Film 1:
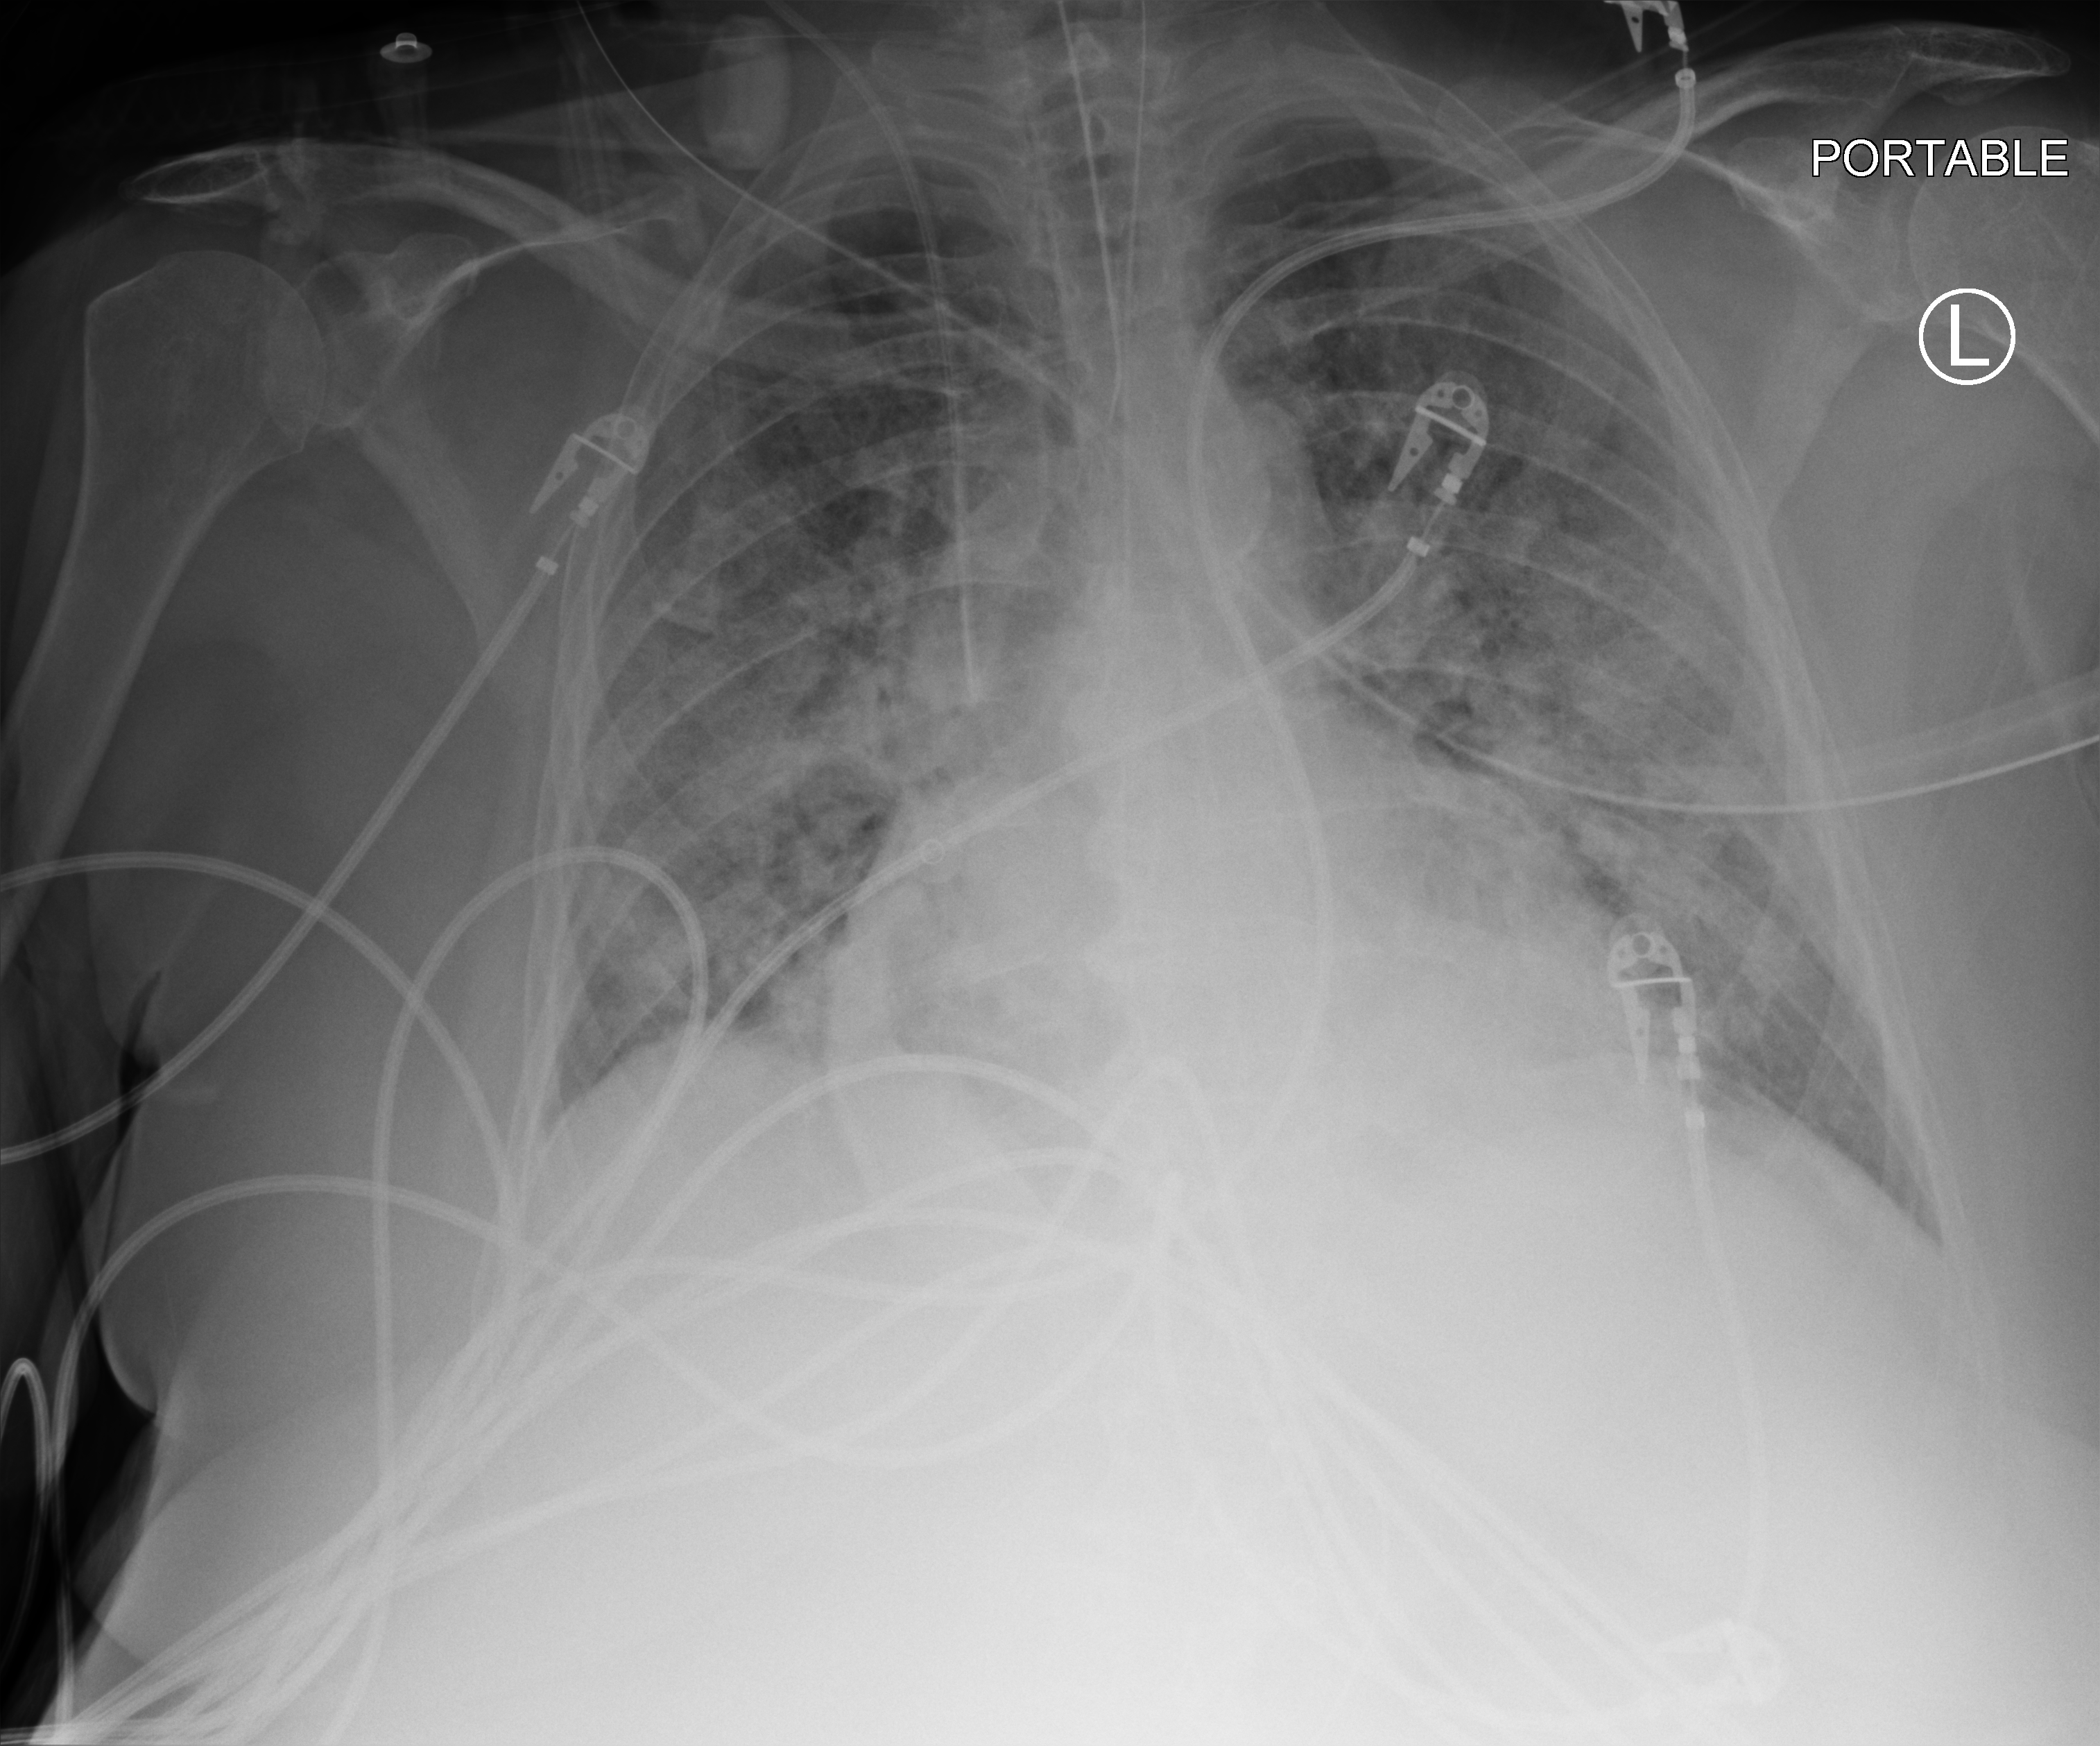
Frontal chest radiograph.
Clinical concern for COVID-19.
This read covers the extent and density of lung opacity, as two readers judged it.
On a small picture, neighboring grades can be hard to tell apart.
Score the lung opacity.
Right lung: one reader saw ground-glass opacity, involving 51–75%; the other saw mixed opacity, mostly ground-glass, involving over 75%. Left lung: one reader saw ground-glass opacity, involving 51–75%; the other saw mixed opacity, mostly ground-glass, involving over 75%.
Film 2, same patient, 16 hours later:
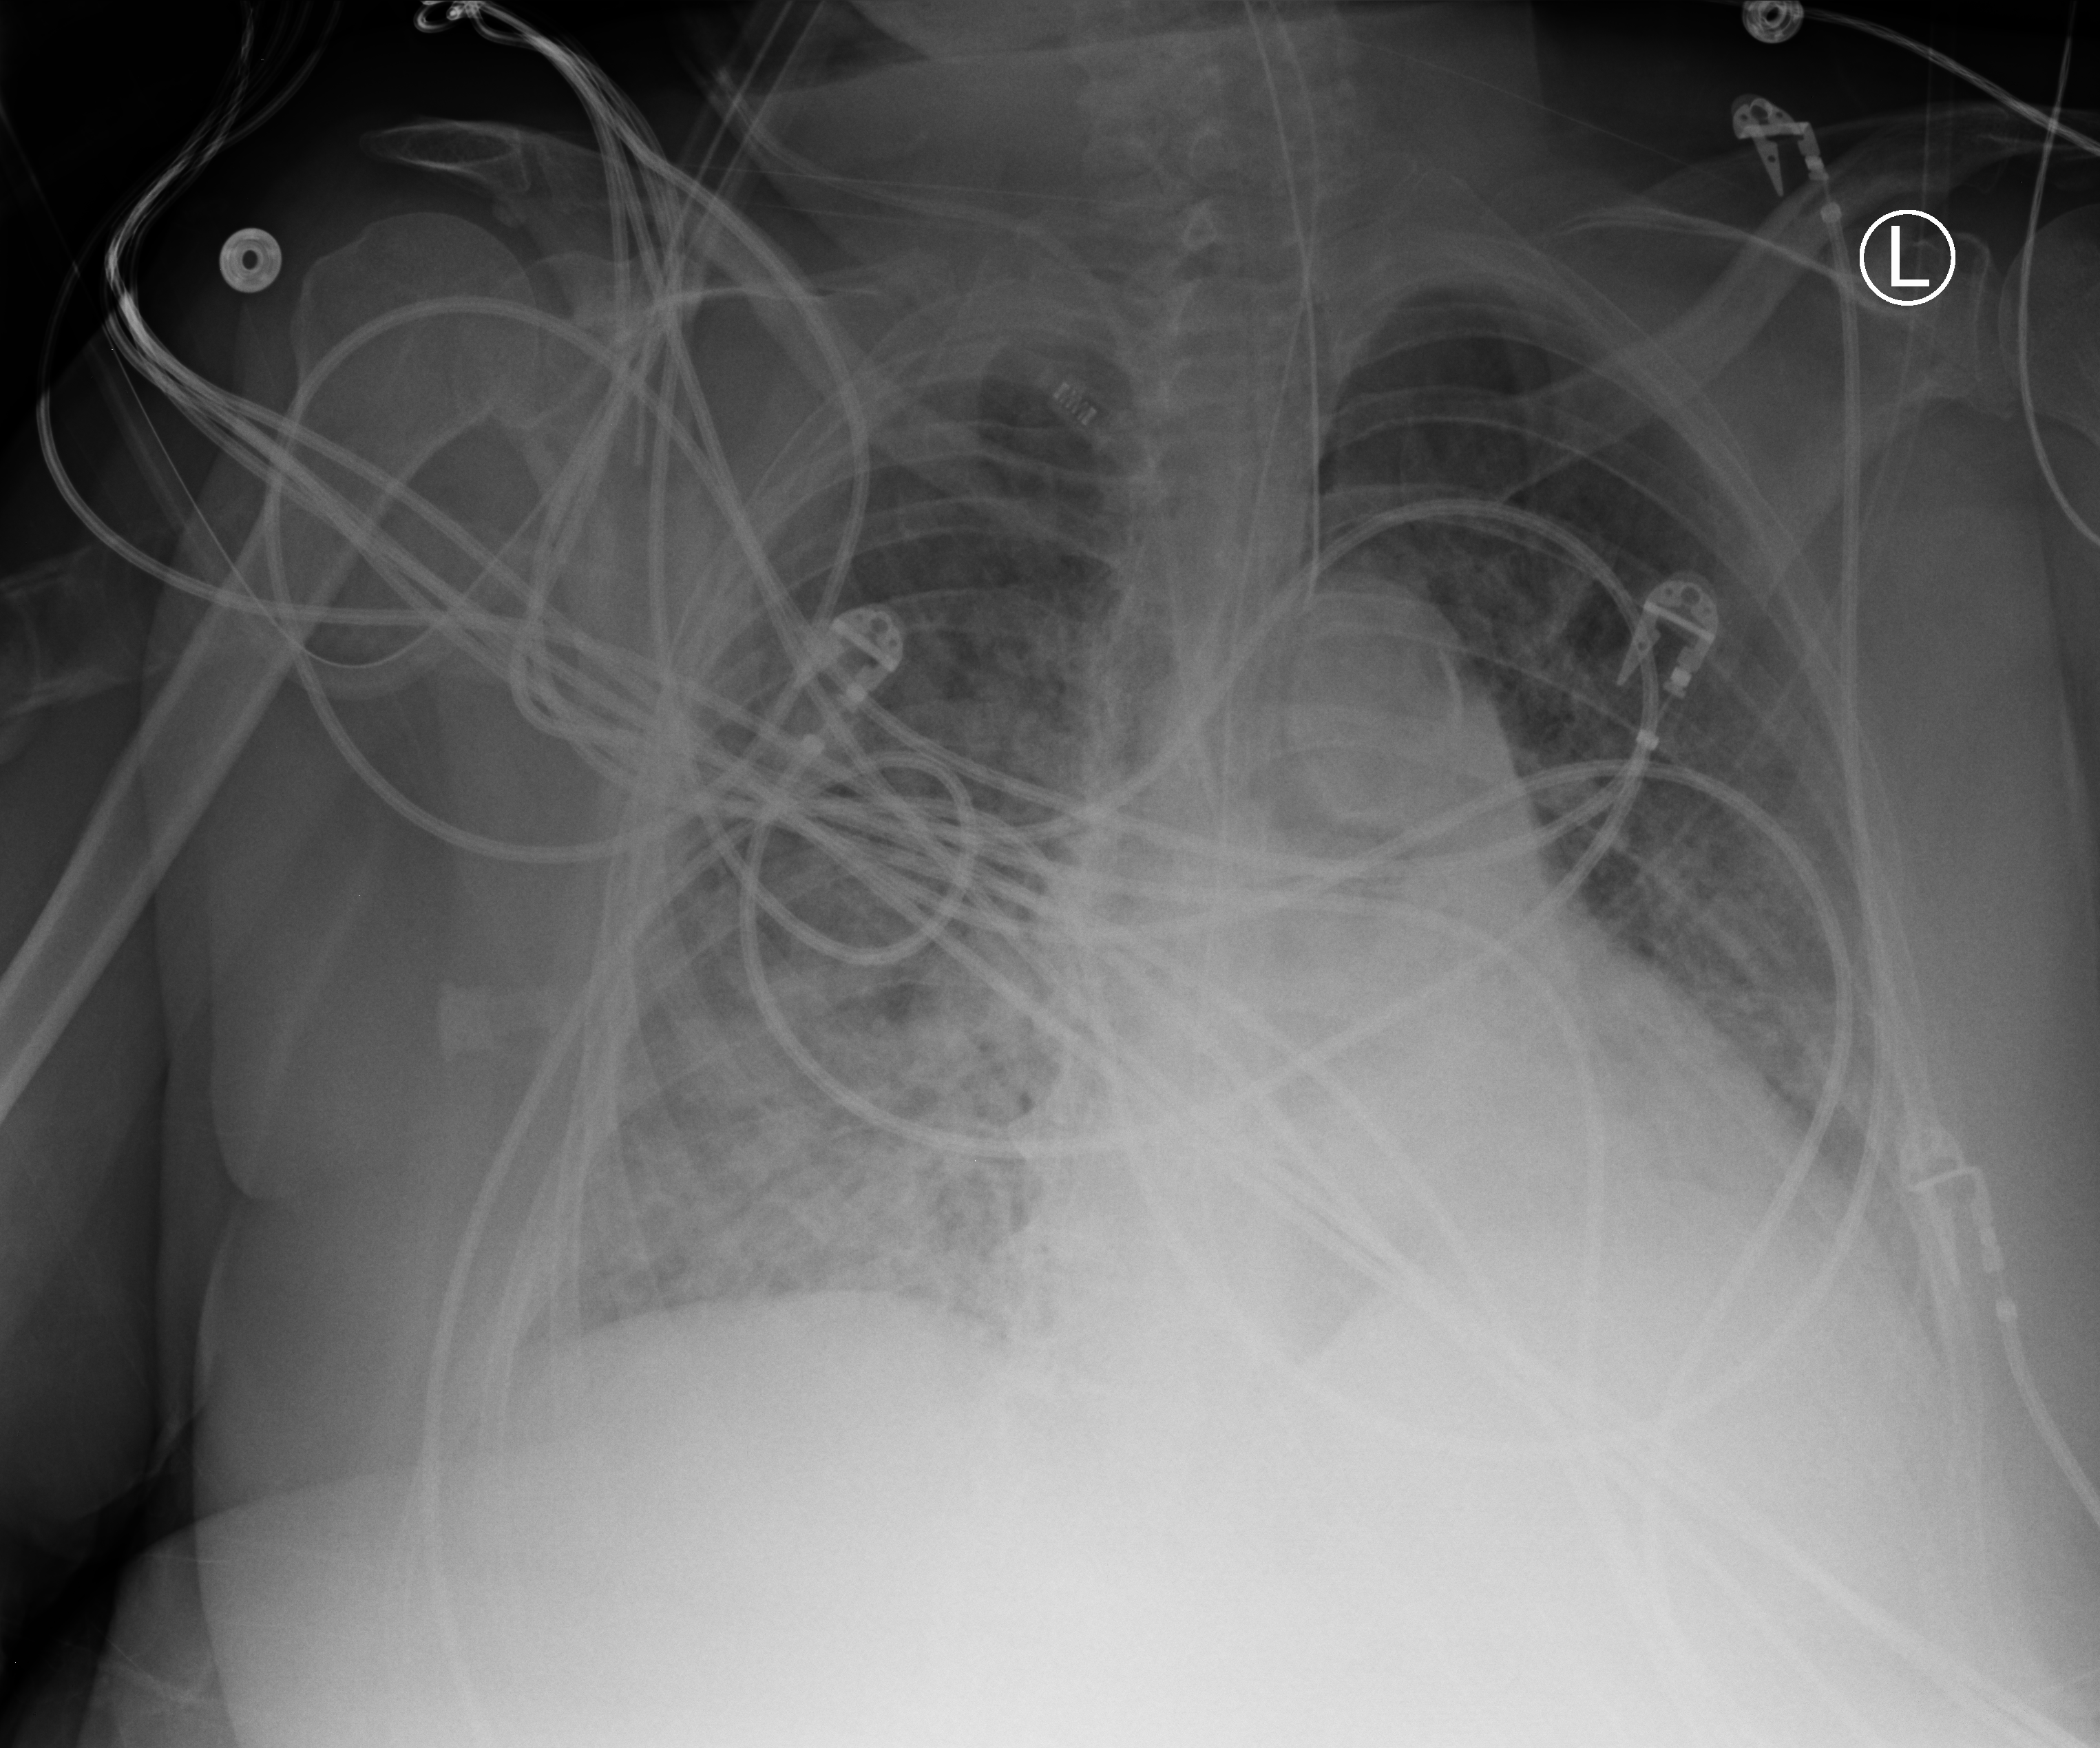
Right lung: one reader saw ground-glass opacity, involving 51–75%; the other saw mixed opacity, mostly ground-glass, involving over 75%. Left lung: one reader saw ground-glass opacity, involving 51–75%; the other saw mixed opacity, mostly consolidation, involving 51–75%.
Mean total extent fell from 7 of 8 on the first film to 6.5 on the last.